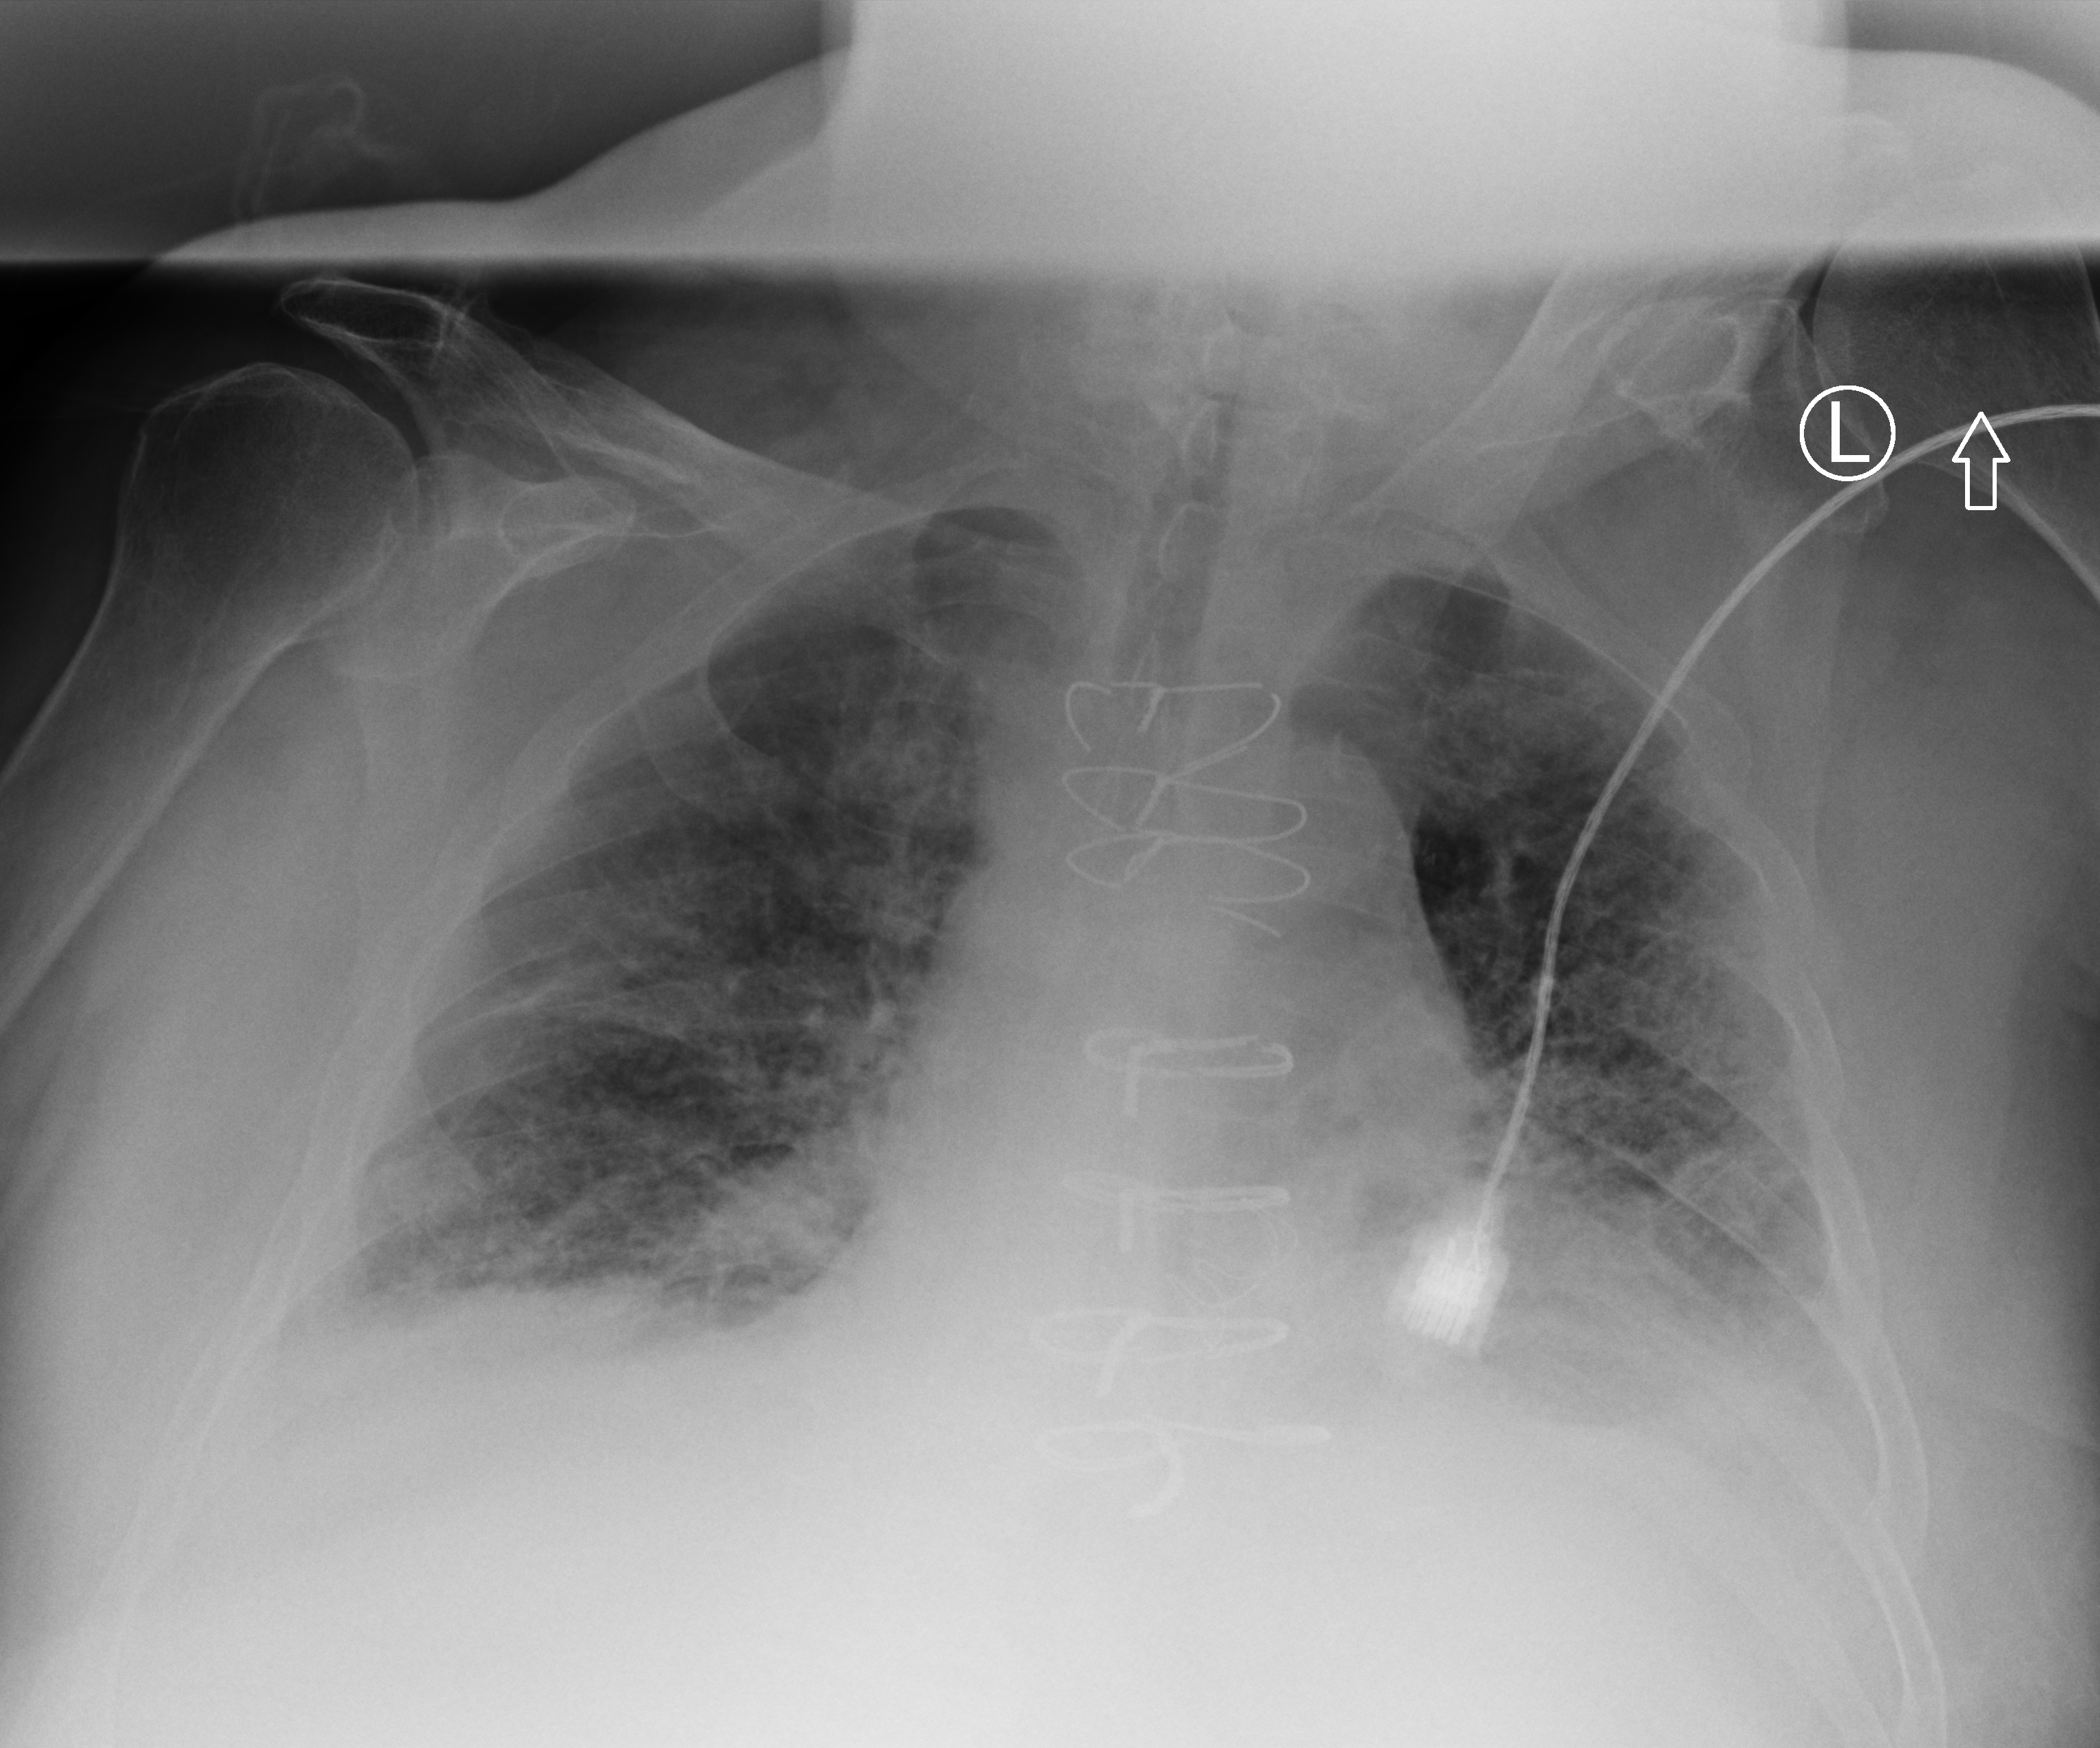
Frontal chest film.
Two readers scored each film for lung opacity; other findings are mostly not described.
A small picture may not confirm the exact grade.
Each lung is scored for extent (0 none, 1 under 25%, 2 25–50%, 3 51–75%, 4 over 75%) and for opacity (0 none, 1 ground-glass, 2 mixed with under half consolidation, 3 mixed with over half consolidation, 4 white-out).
Reader 1: extent right 2, left 2 (total 4); opacity right 2, left 2 (total 4).
Reader 2: extent right 2, left 2 (total 4); opacity right 1, left 1 (total 2).